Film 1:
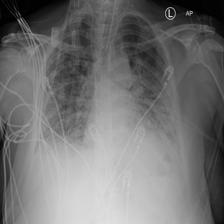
Frontal chest film.
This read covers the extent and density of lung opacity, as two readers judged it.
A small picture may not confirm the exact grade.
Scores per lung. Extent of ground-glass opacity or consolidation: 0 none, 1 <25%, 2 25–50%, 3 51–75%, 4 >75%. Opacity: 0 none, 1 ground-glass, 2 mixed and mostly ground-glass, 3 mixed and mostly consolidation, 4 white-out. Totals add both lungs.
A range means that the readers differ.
Right lung extent 3–4, opacity 1–2; left lung extent 3, opacity 2–3. Mean totals: extent 6.5 of 8, opacity 4 of 8.
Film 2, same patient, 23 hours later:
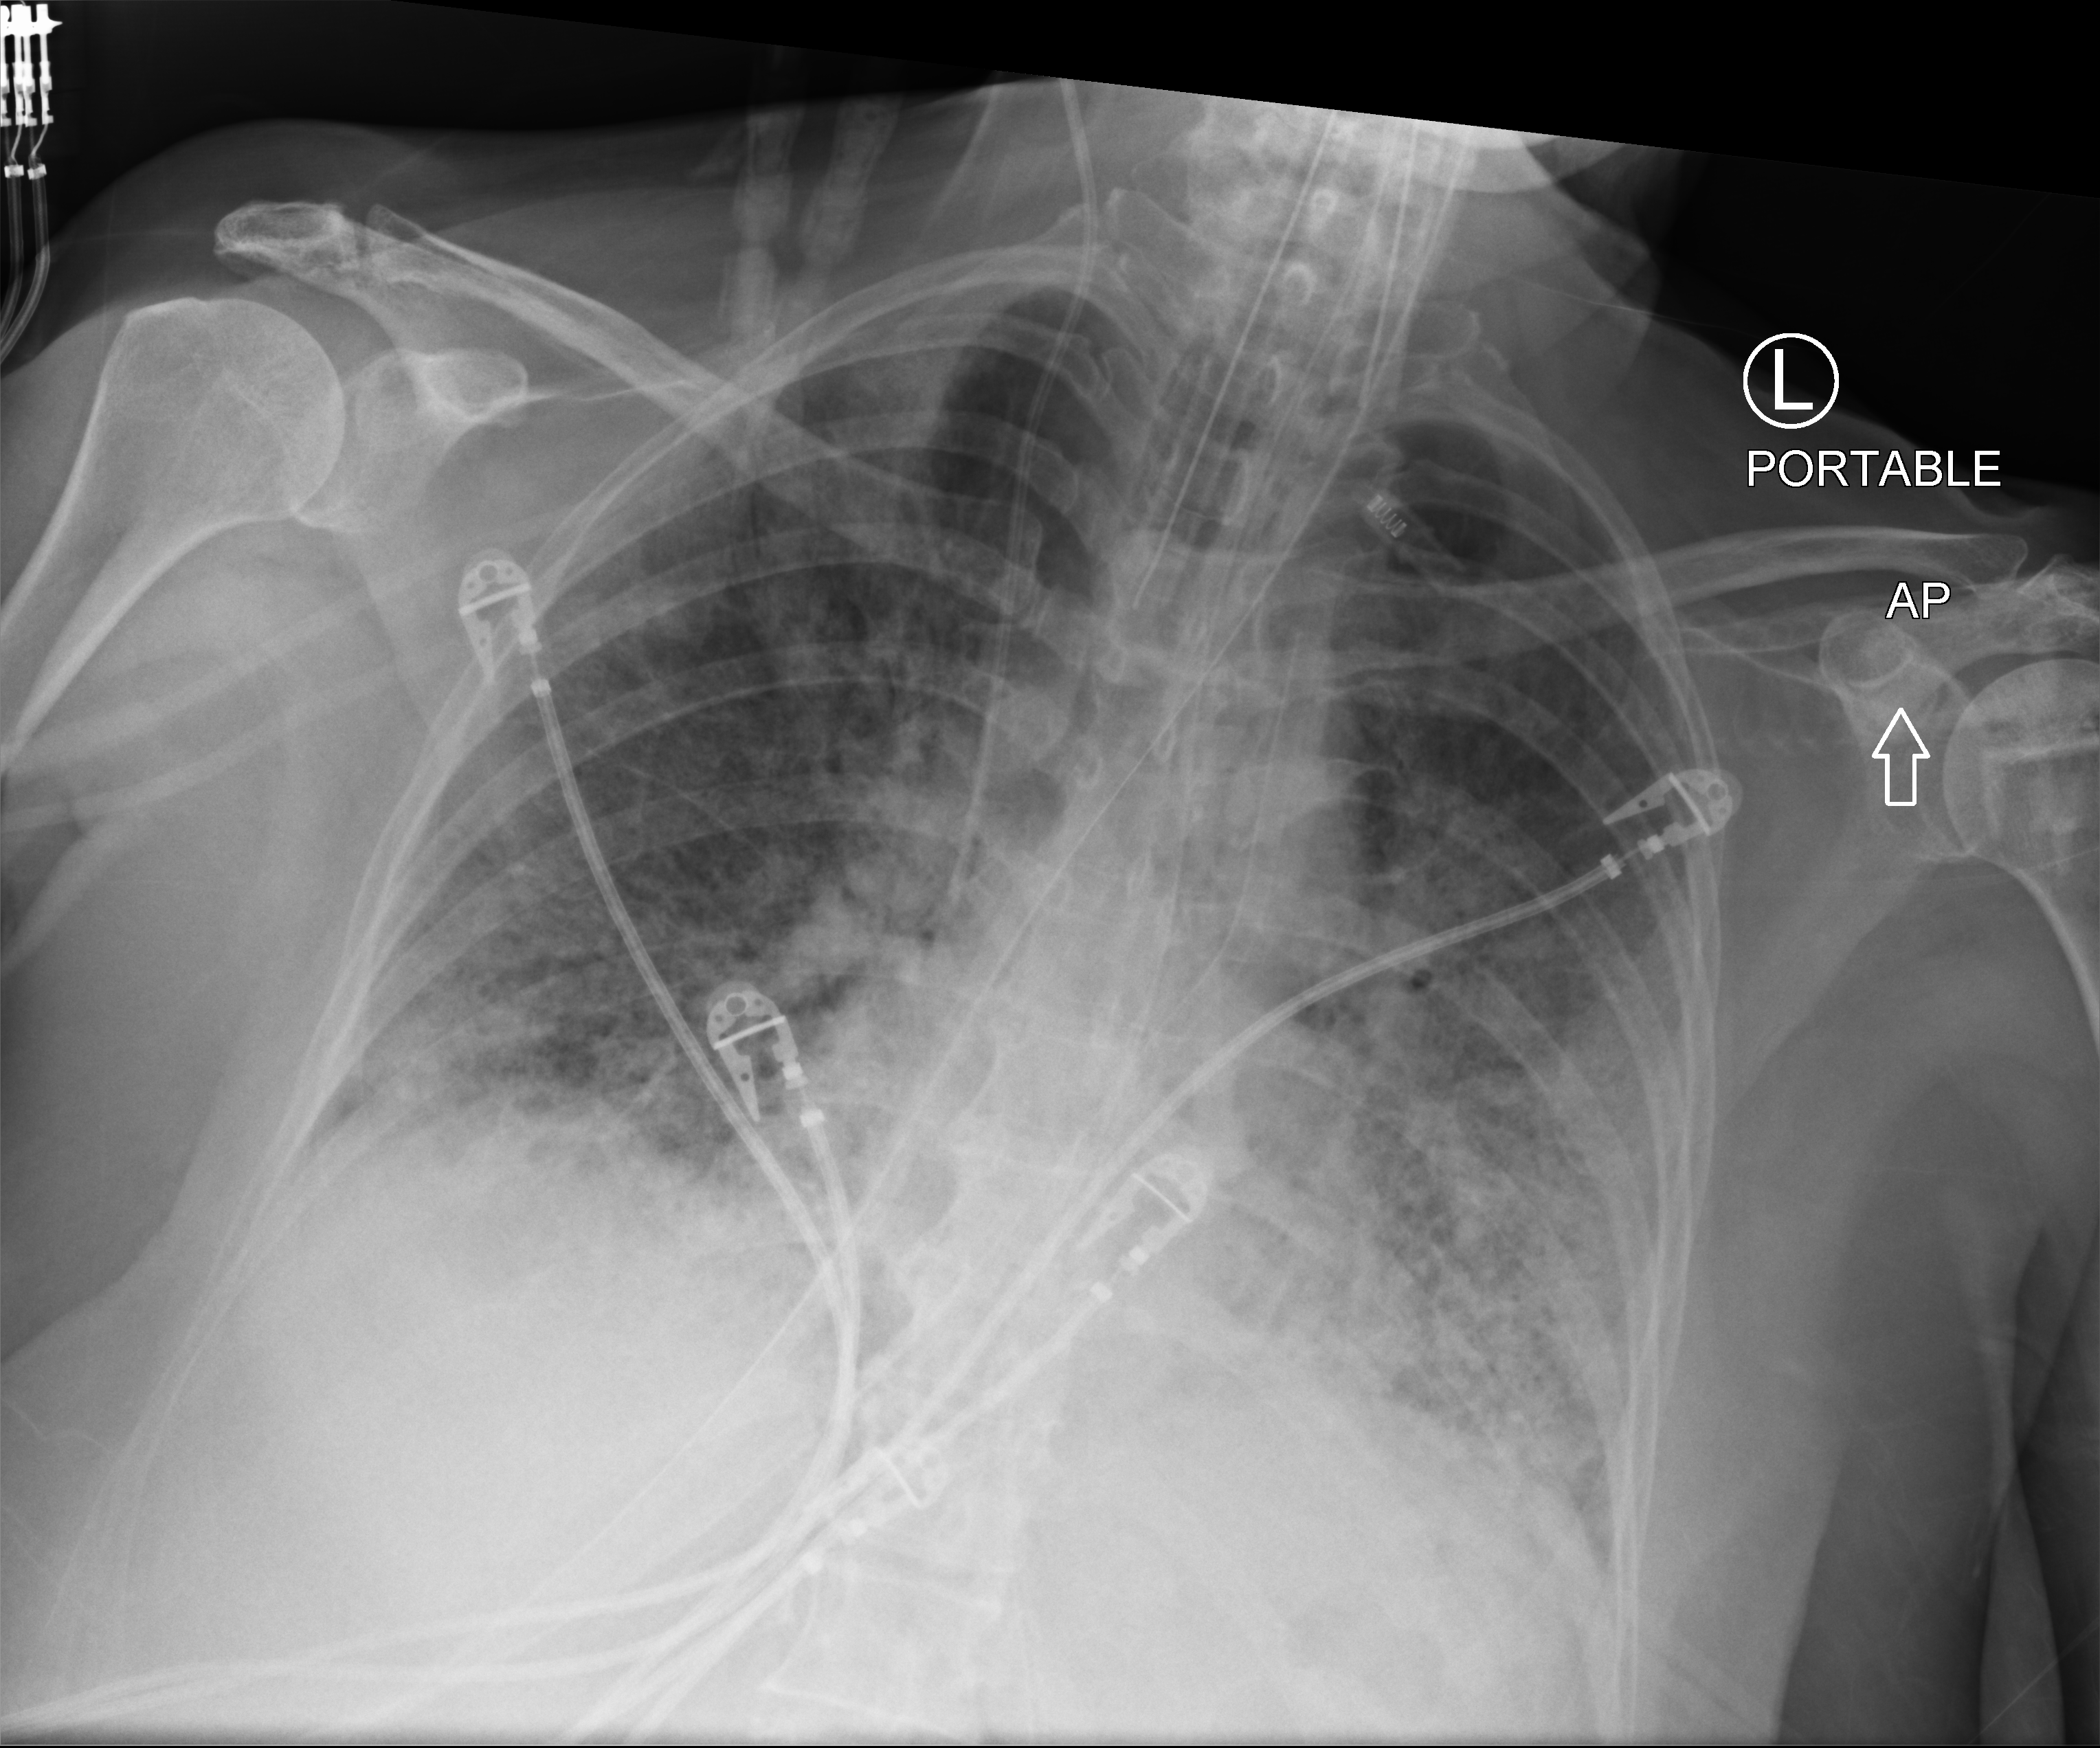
Right lung extent 3–4, opacity 1–2; left lung extent 3, opacity 2–3. Mean totals: extent 6.5 of 8, opacity 4 of 8.
Mean total extent is 6.5 of 8 on both the first and the last film.